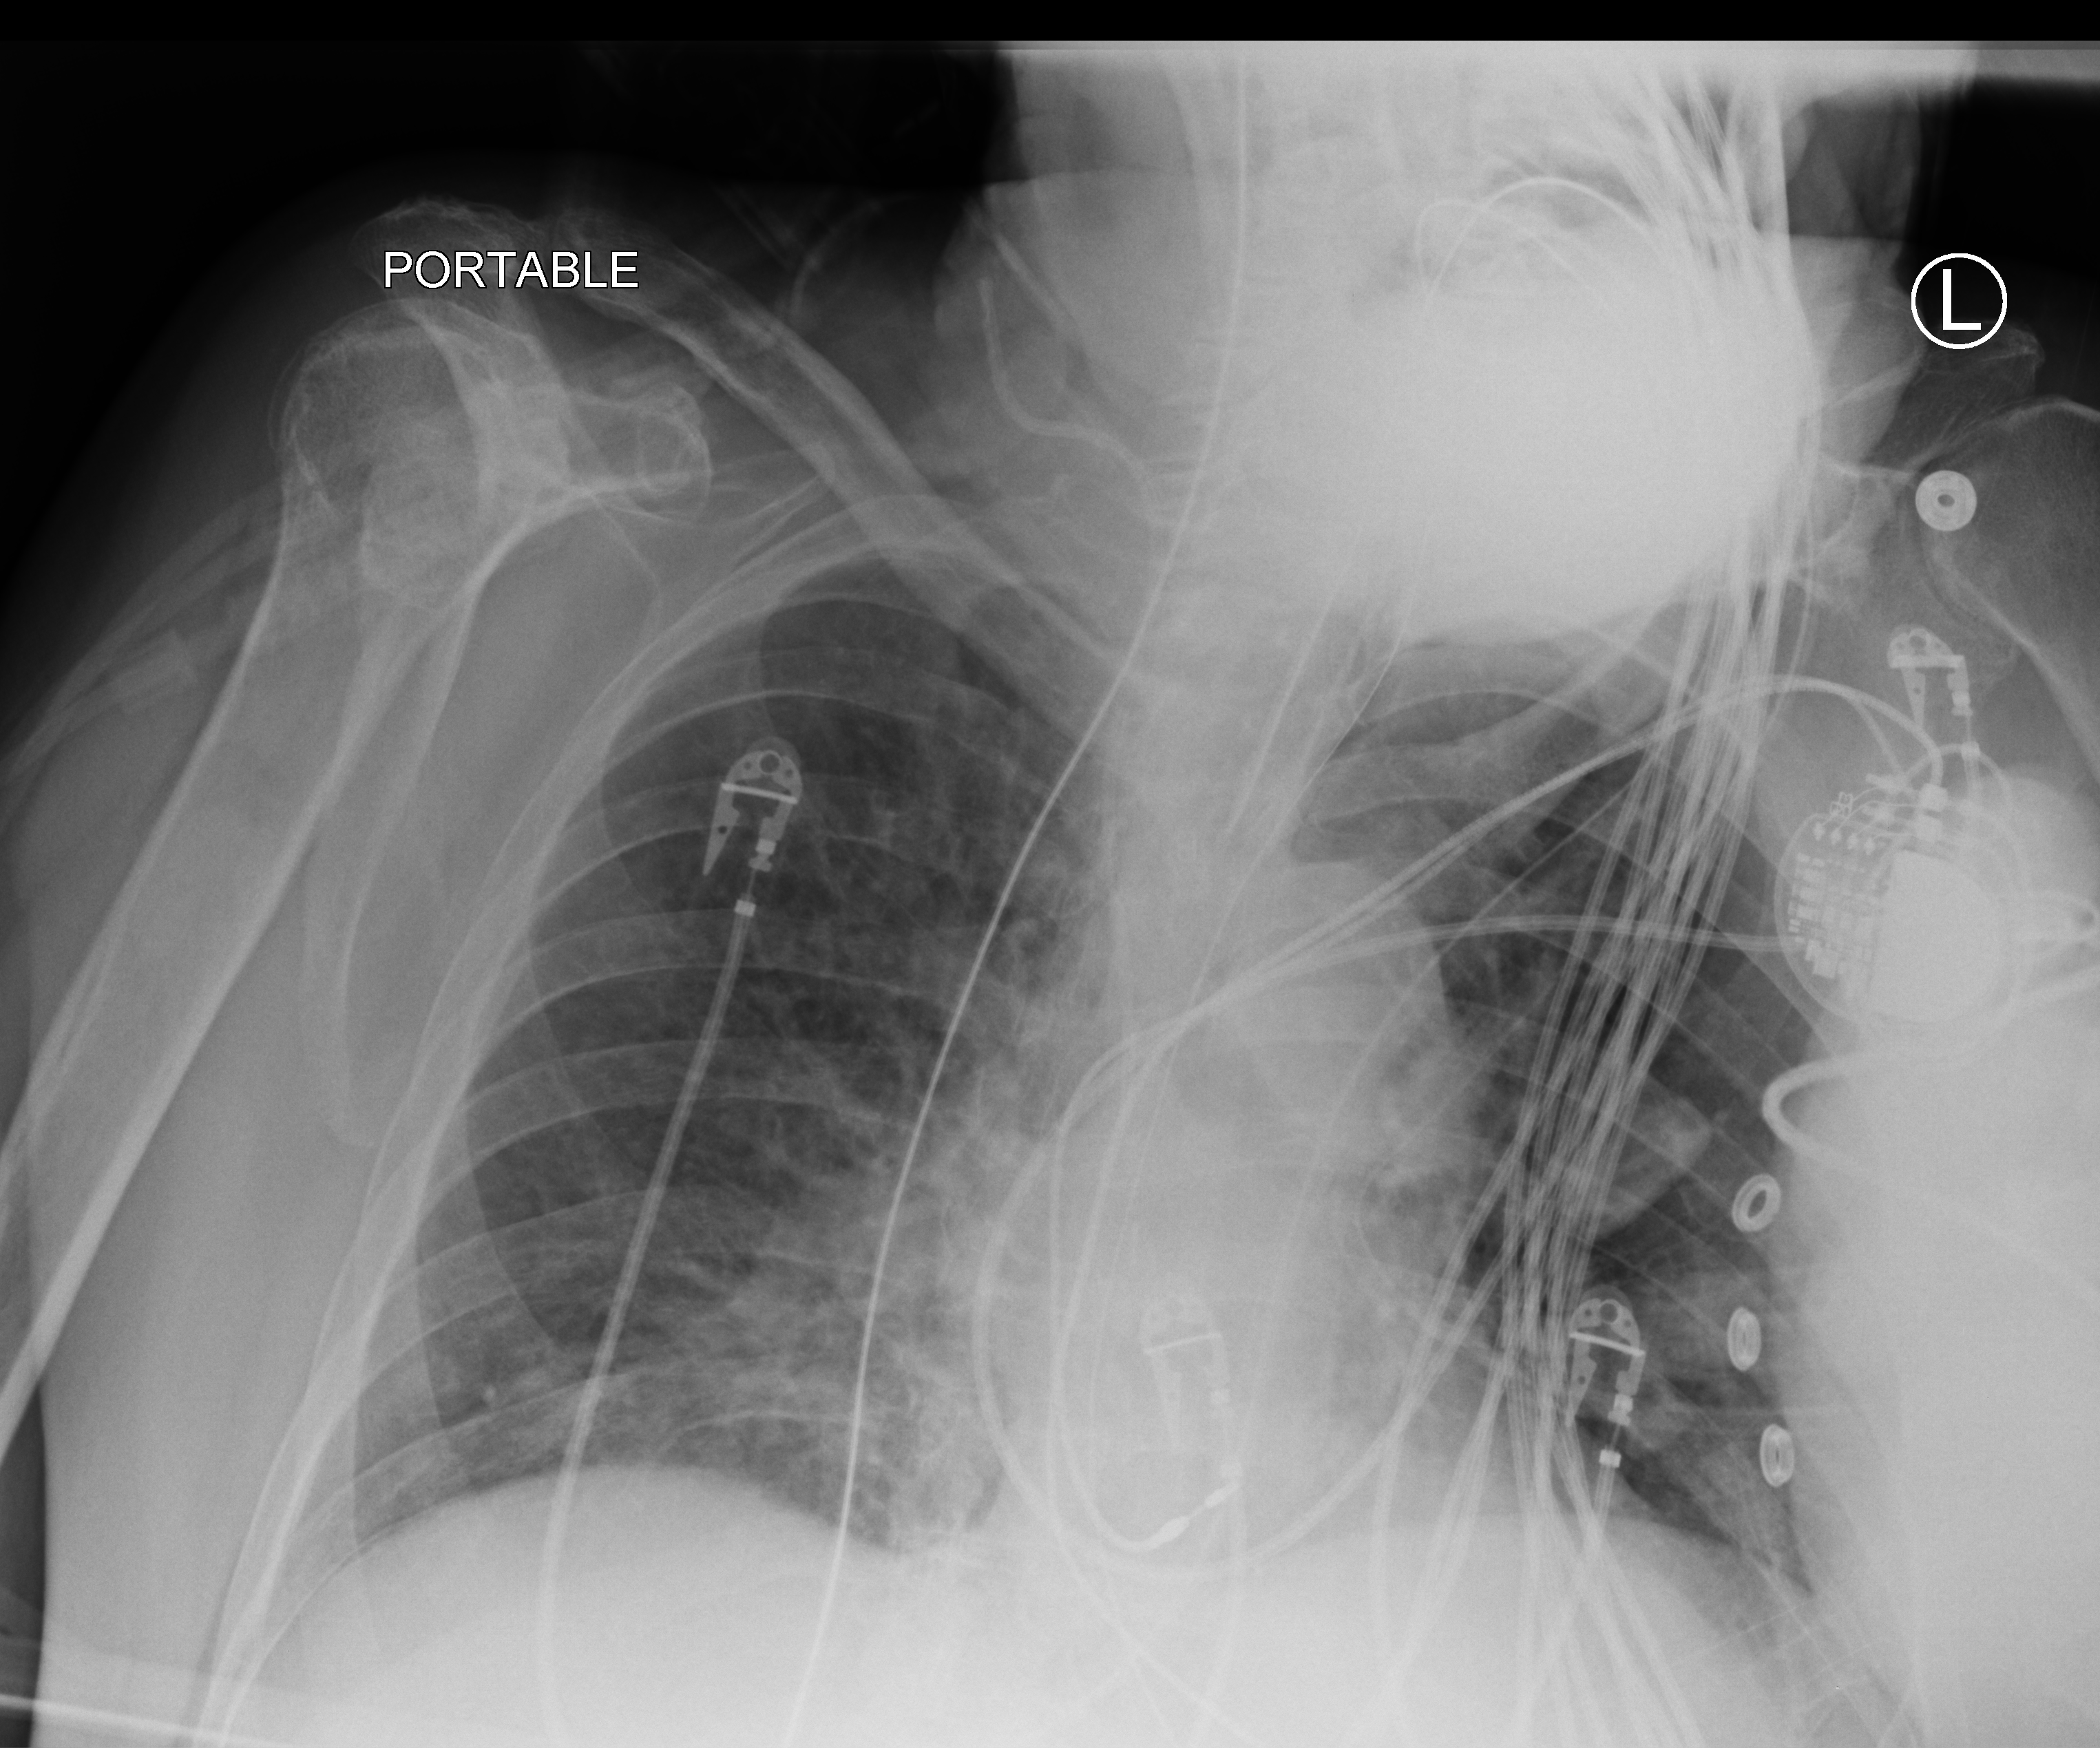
Chest X-ray, frontal view.
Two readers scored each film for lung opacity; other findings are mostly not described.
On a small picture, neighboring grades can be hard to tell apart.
Right lung: mixed opacity, mostly ground-glass, involving 25–50%. Left lung: clear.